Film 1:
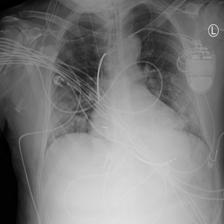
Frontal chest radiograph.
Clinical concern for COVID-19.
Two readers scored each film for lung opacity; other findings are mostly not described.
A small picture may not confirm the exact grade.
Right lung: mixed opacity, mostly ground-glass, involving 51–75%. Left lung: mixed opacity, mostly ground-glass, involving 25–50%.
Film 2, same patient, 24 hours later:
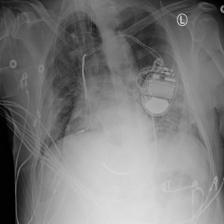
Right lung: mixed opacity, mostly ground-glass, involving 25–50%. Left lung: mixed opacity, mostly ground-glass, involving 25–50%.
Mean total extent fell from 5 of 8 on the first film to 4 on the last.